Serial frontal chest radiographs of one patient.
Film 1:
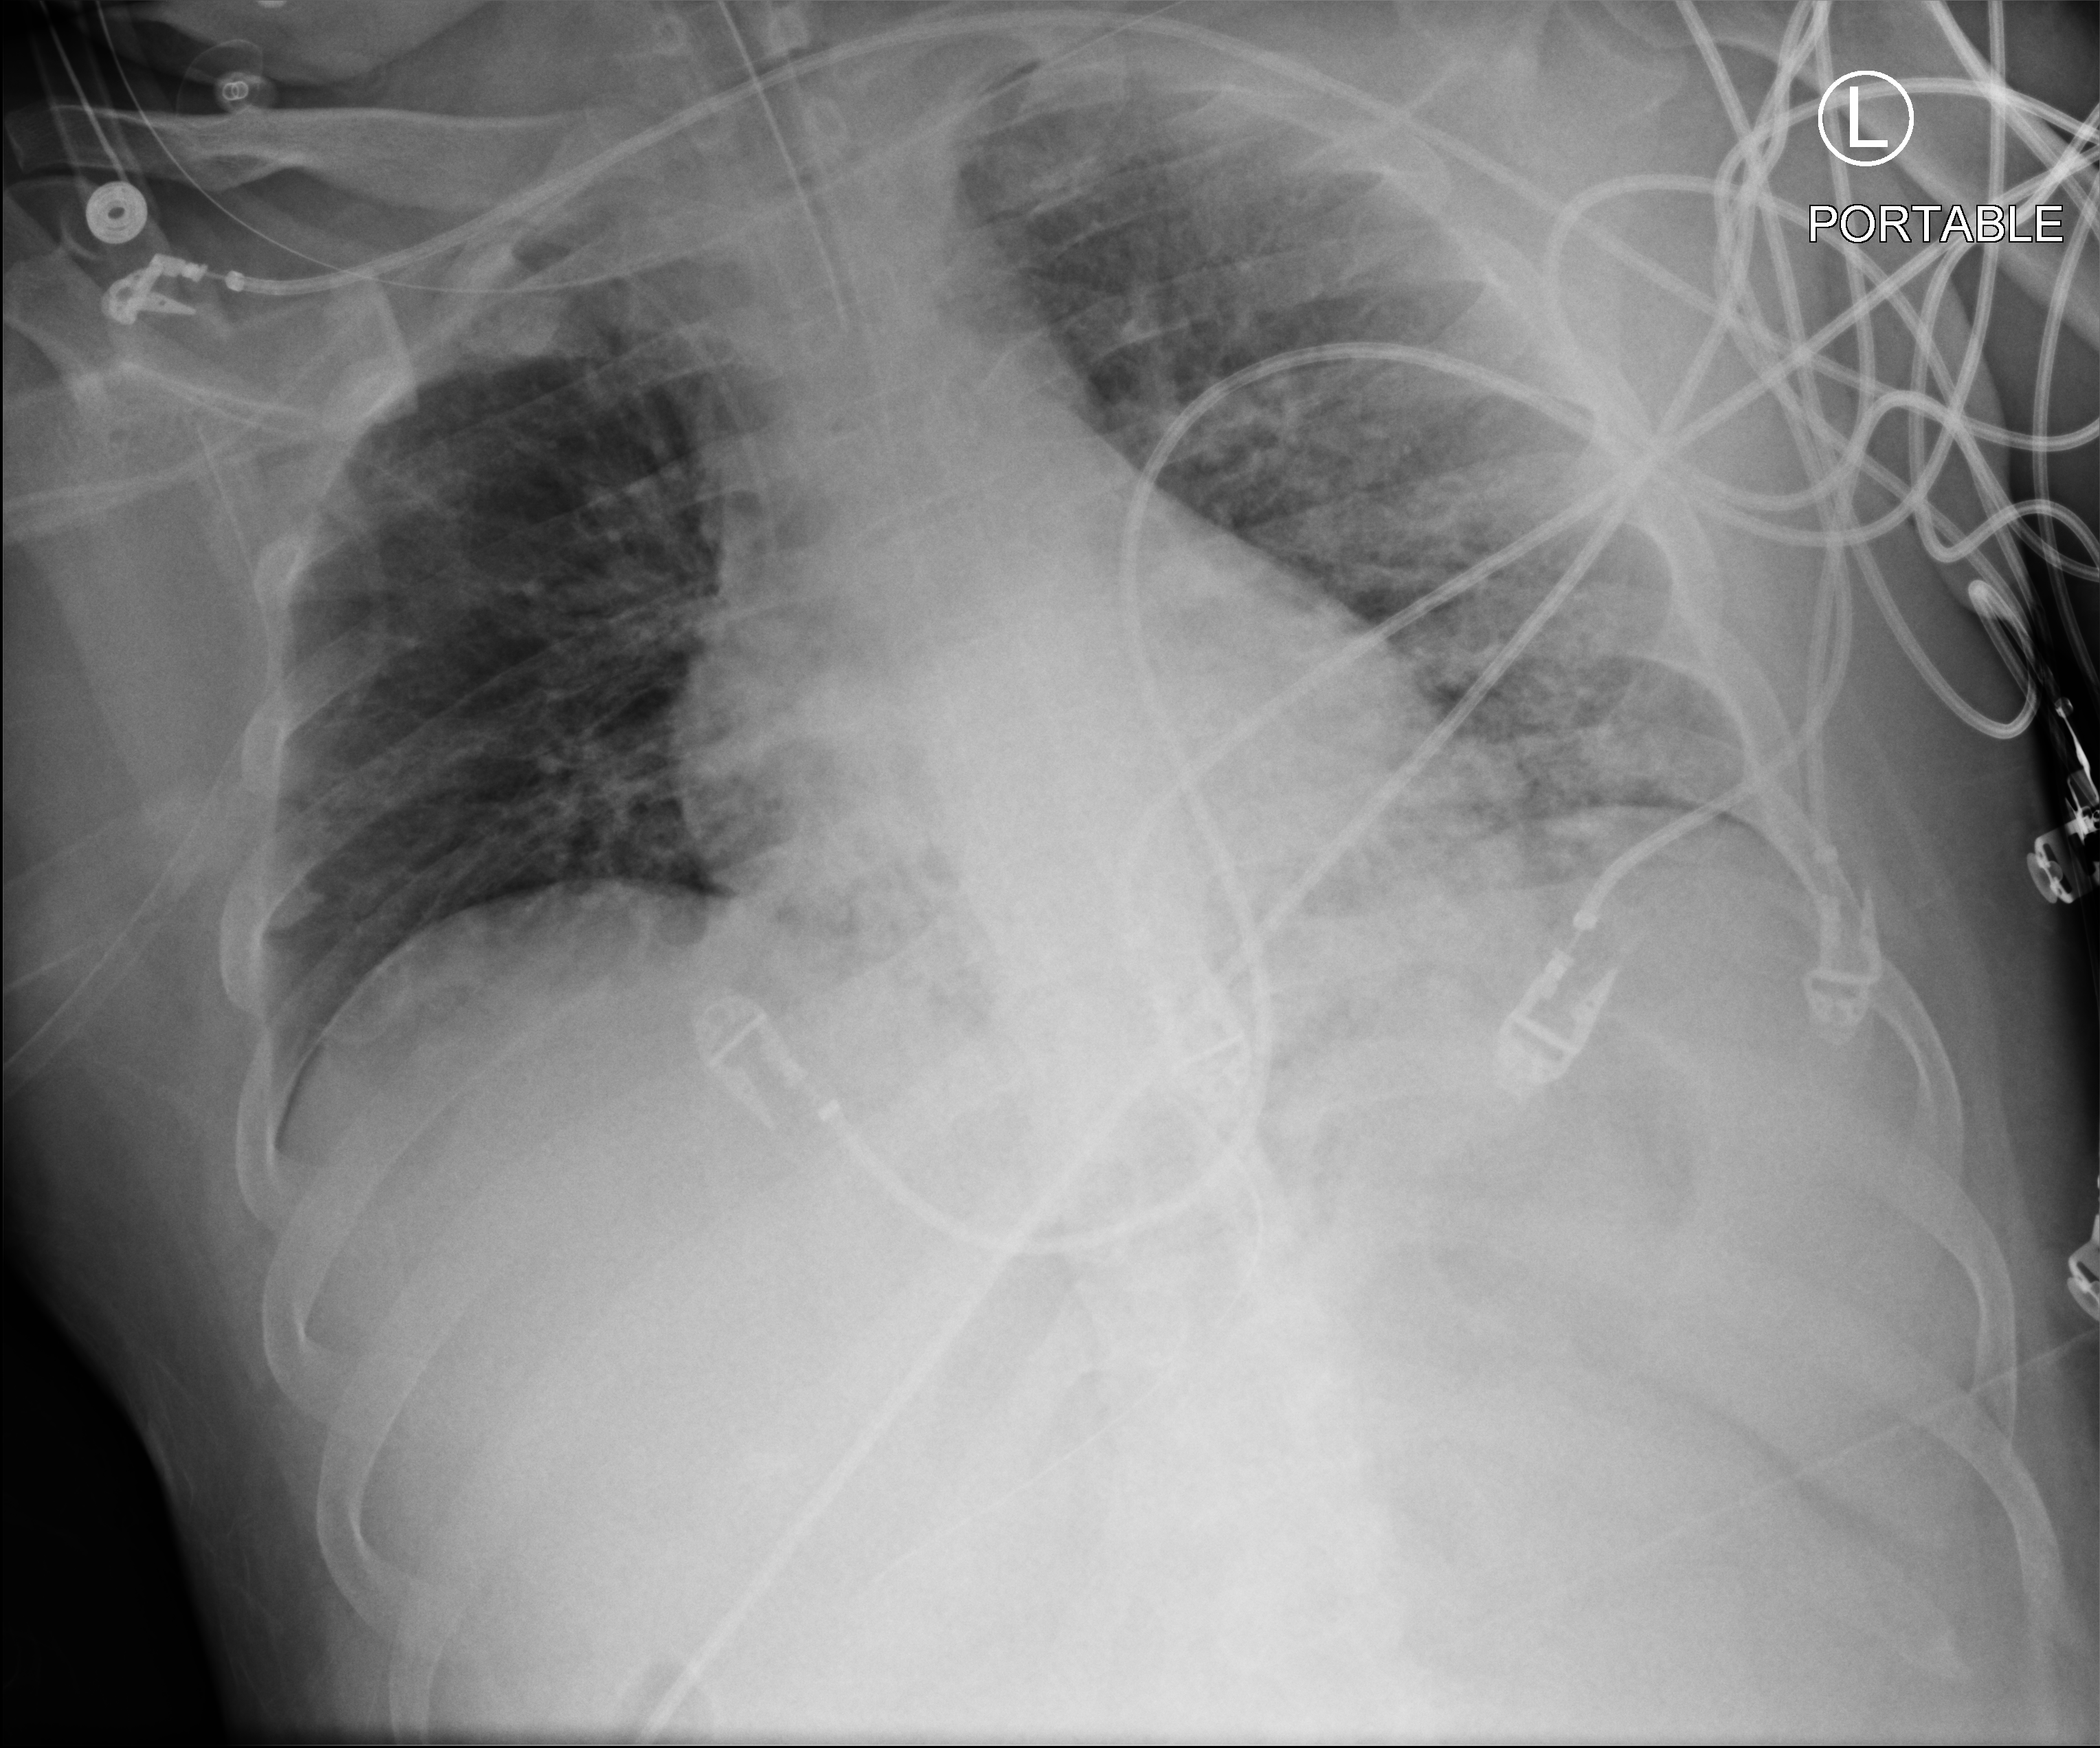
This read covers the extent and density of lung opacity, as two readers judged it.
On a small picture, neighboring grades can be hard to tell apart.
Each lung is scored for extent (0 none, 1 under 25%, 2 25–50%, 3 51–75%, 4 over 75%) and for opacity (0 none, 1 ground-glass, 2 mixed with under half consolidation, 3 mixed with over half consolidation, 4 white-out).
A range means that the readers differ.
Right lung extent 2, opacity 2; left lung extent 2–3, opacity 2. Mean totals: extent 4.5 of 8, opacity 4 of 8.
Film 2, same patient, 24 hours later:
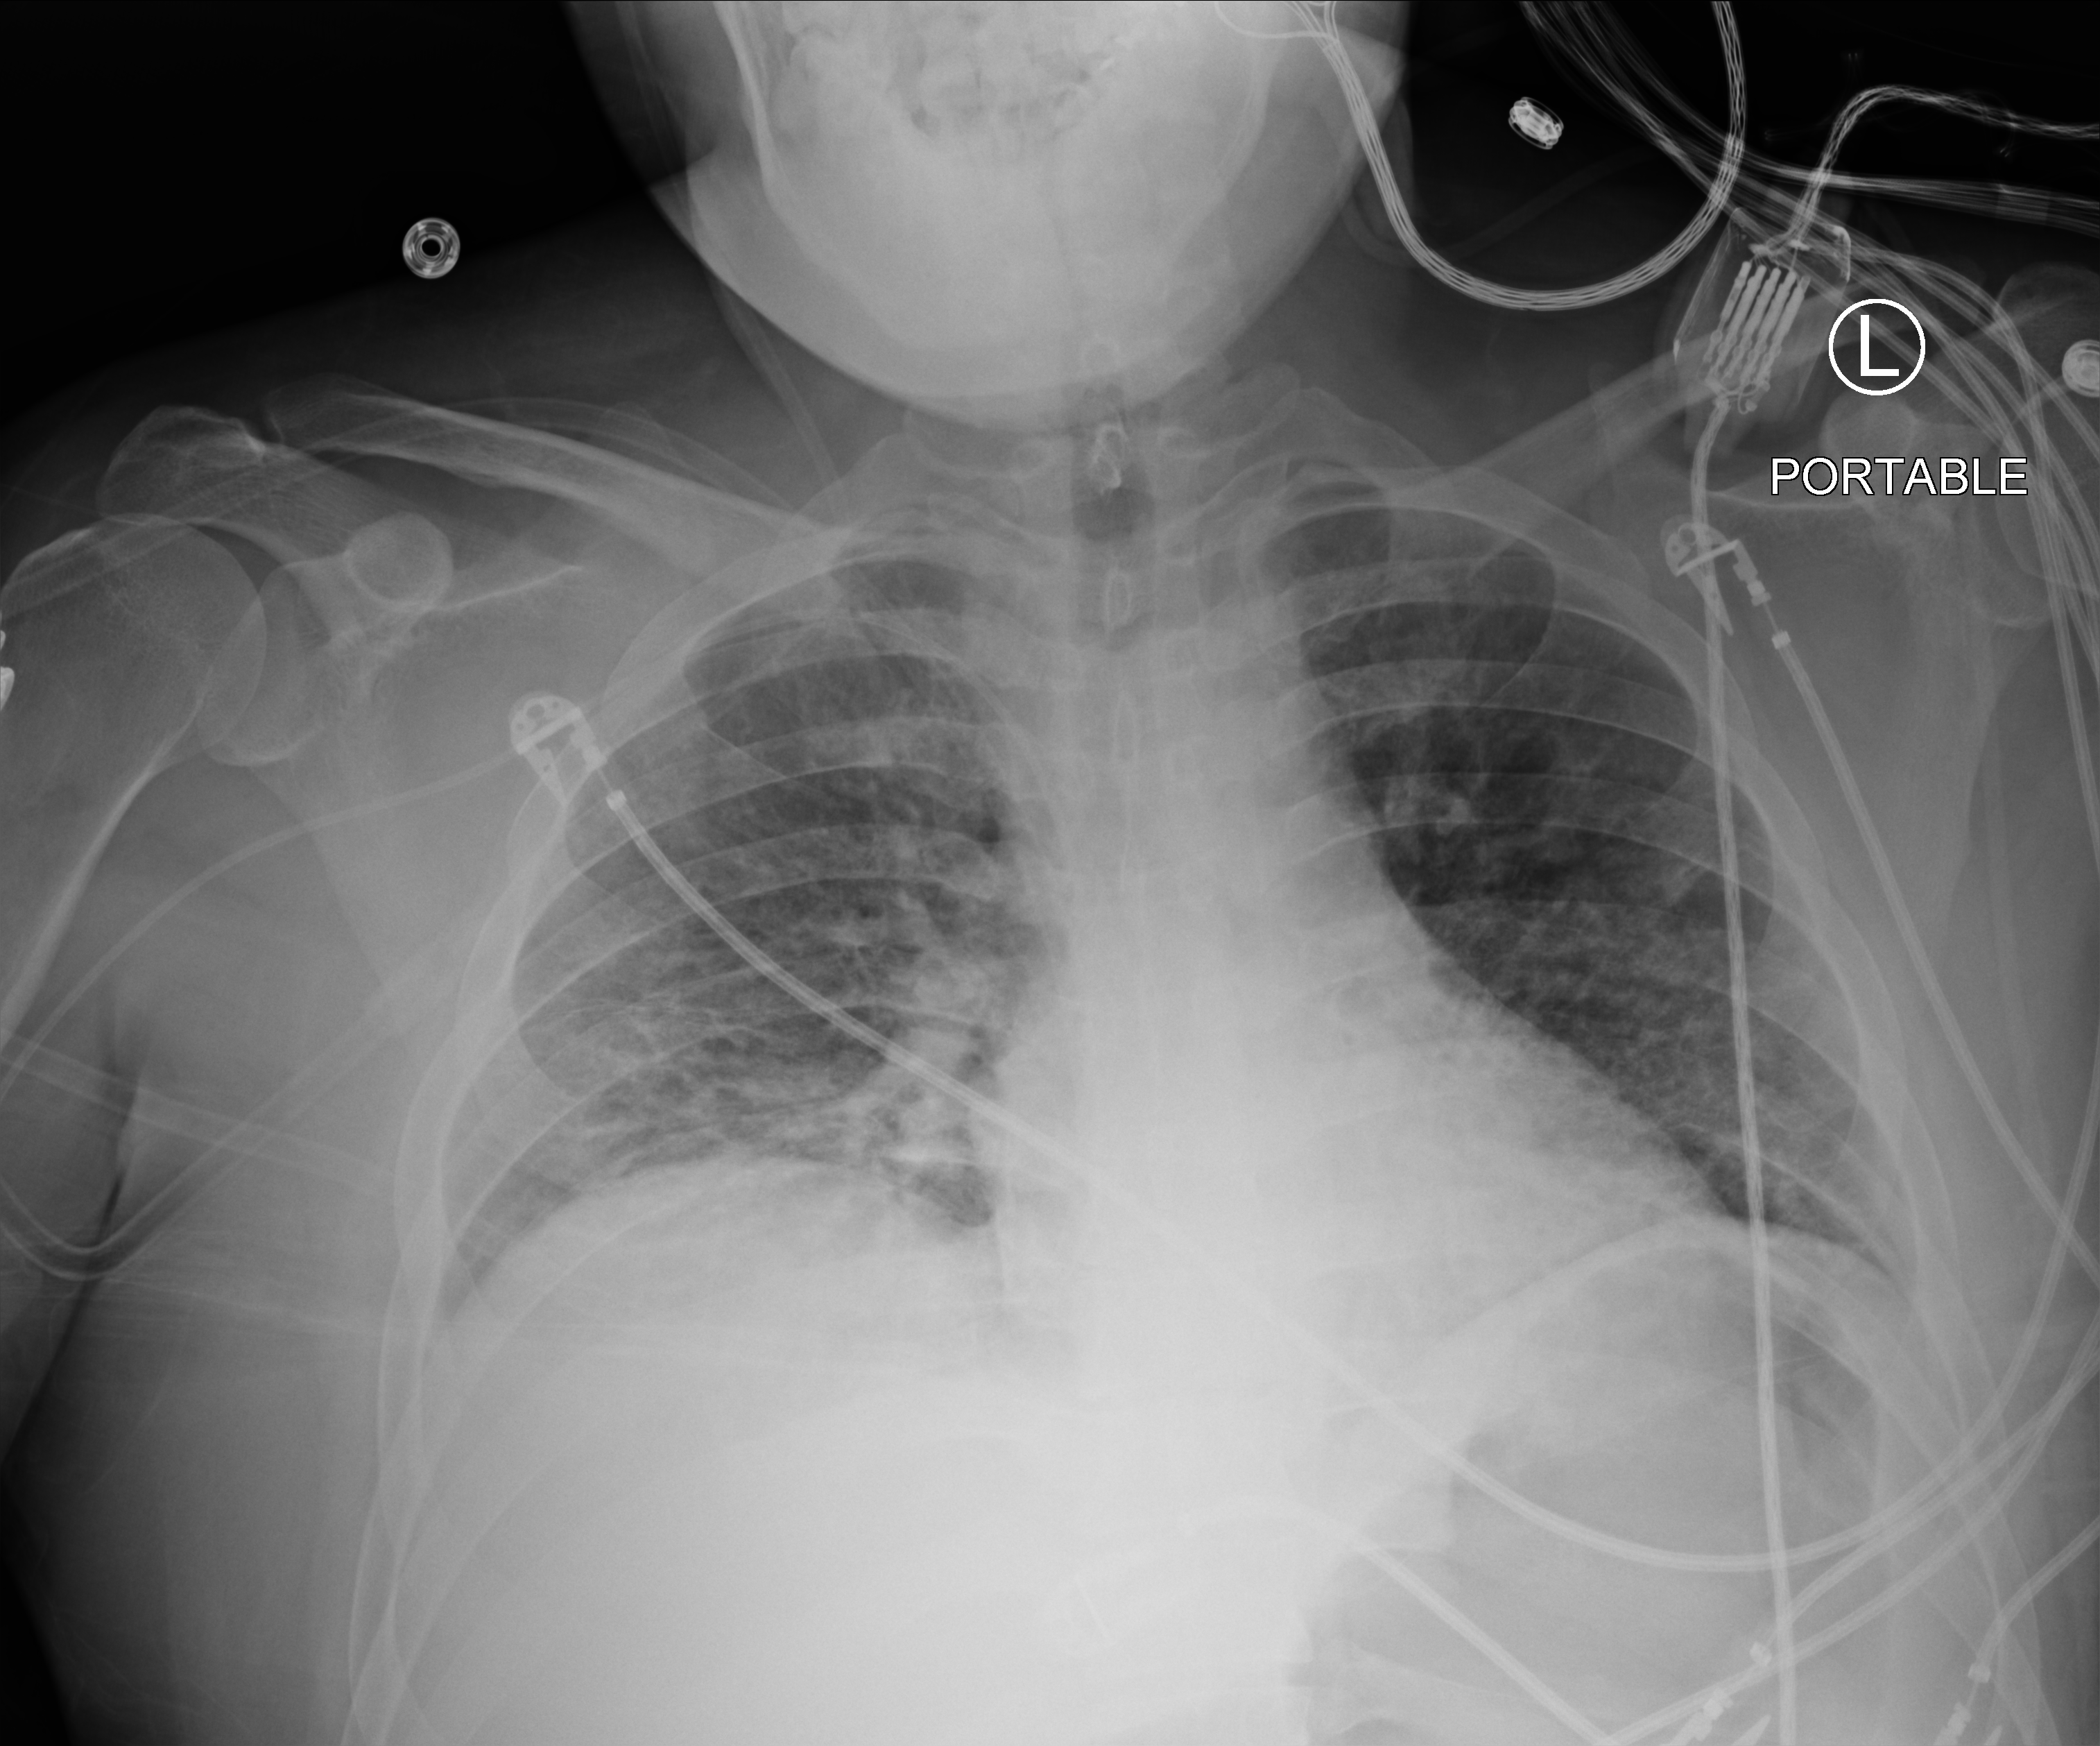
Right lung extent 1–2, opacity 2; left lung extent 2, opacity 2. Mean totals: extent 3.5 of 8, opacity 4 of 8.
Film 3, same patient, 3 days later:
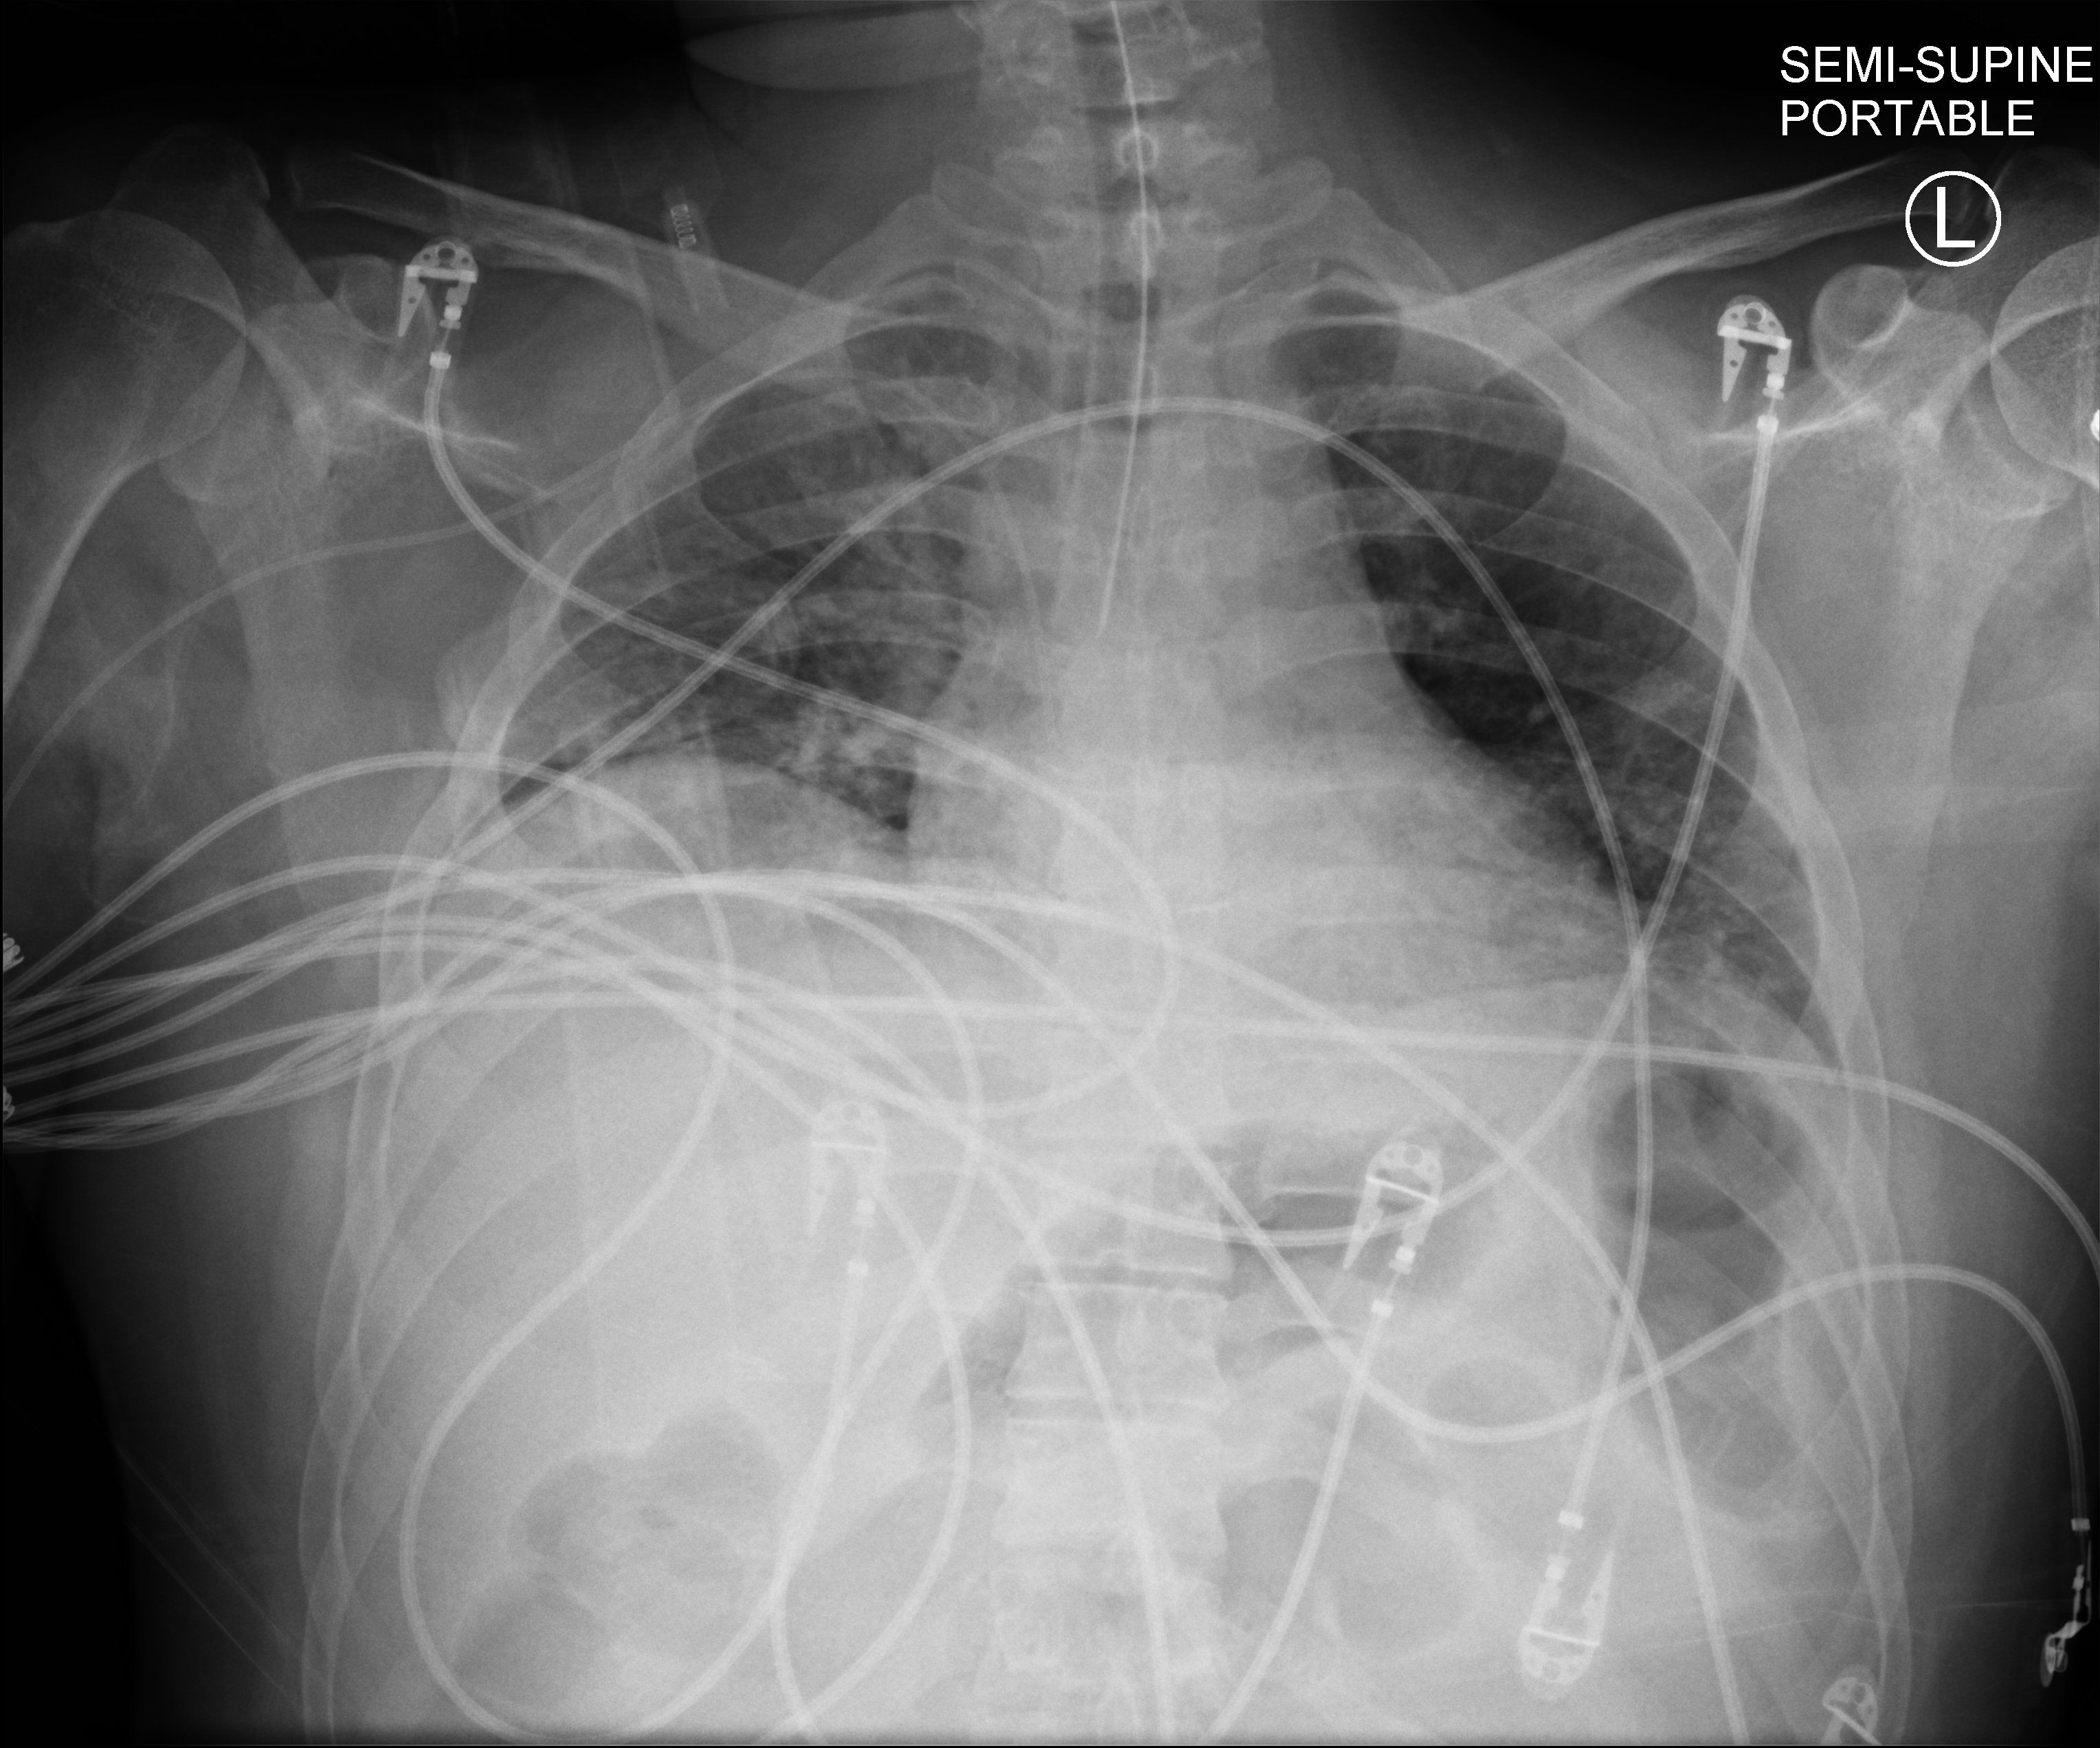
Right lung extent 1–3, opacity 1–2; left lung extent 1, opacity 1–2. Mean totals: extent 3 of 8, opacity 3 of 8.
From the first film to the last, mean total extent fell from 4.5 to 3 of 8.